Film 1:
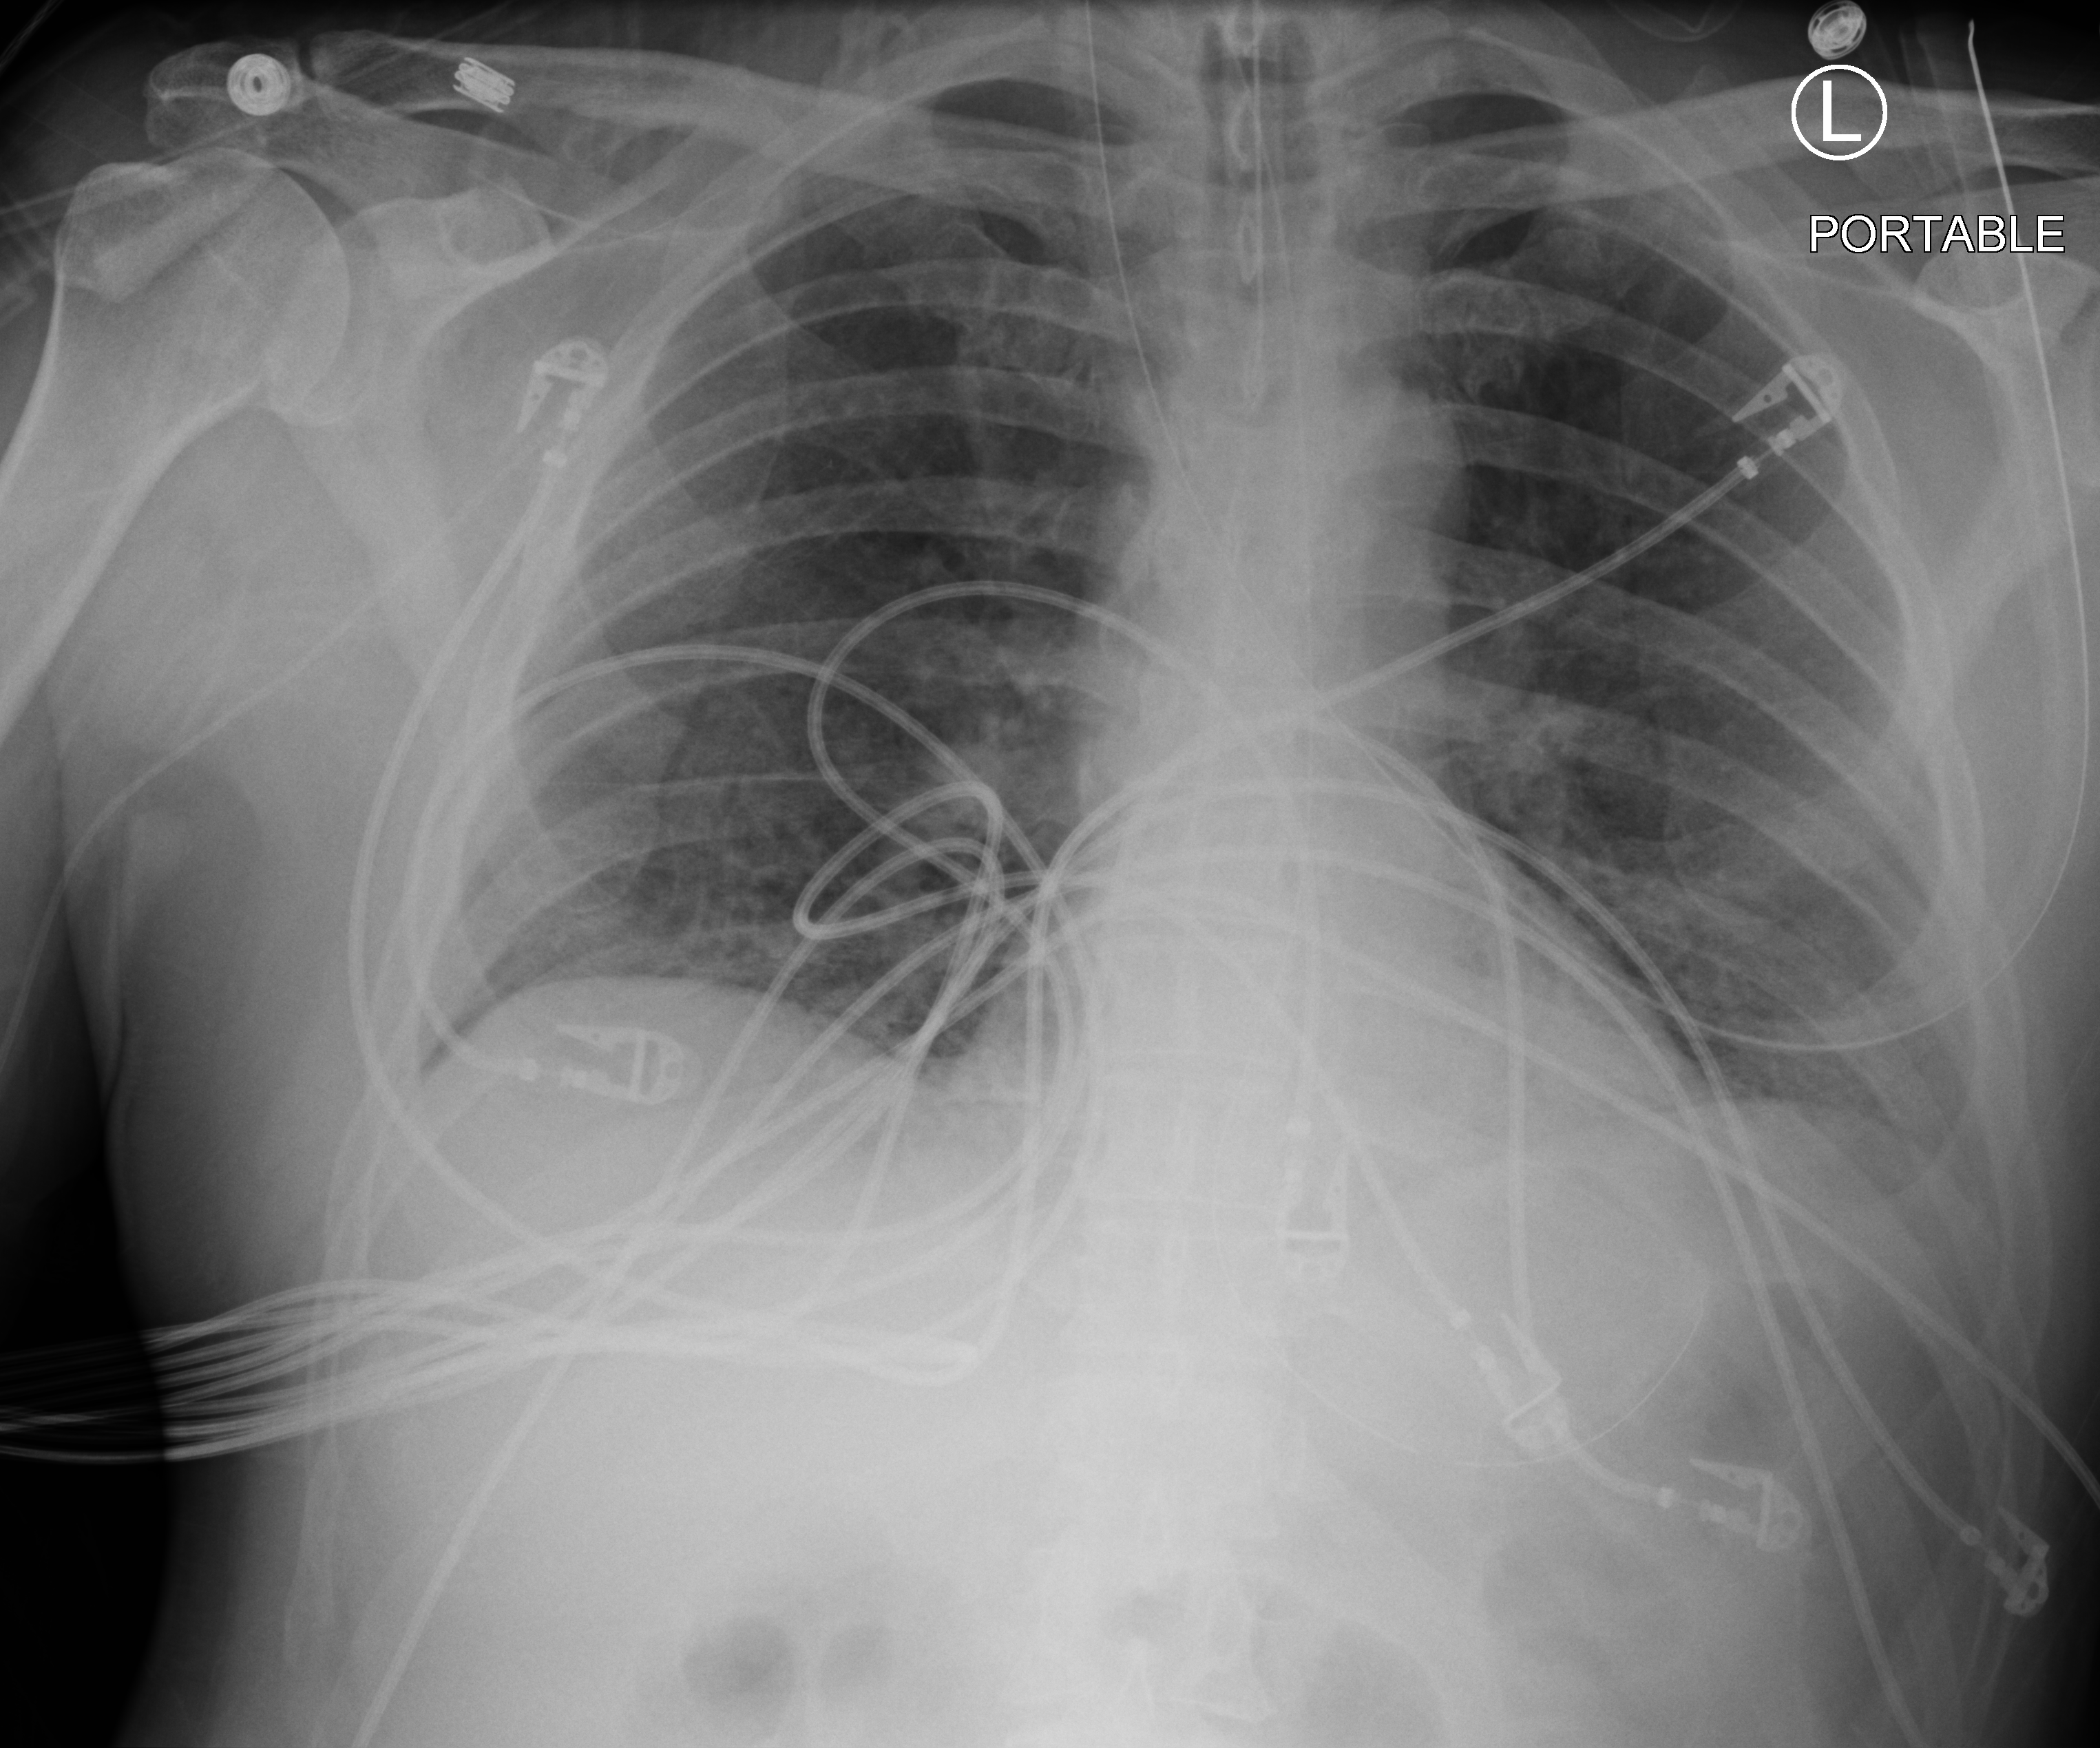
Chest X-ray, frontal view.
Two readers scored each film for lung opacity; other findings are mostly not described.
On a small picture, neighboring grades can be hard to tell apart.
Right lung: ground-glass opacity, involving up to 50% (readers differ). Left lung: ground-glass opacity, involving under 25%.
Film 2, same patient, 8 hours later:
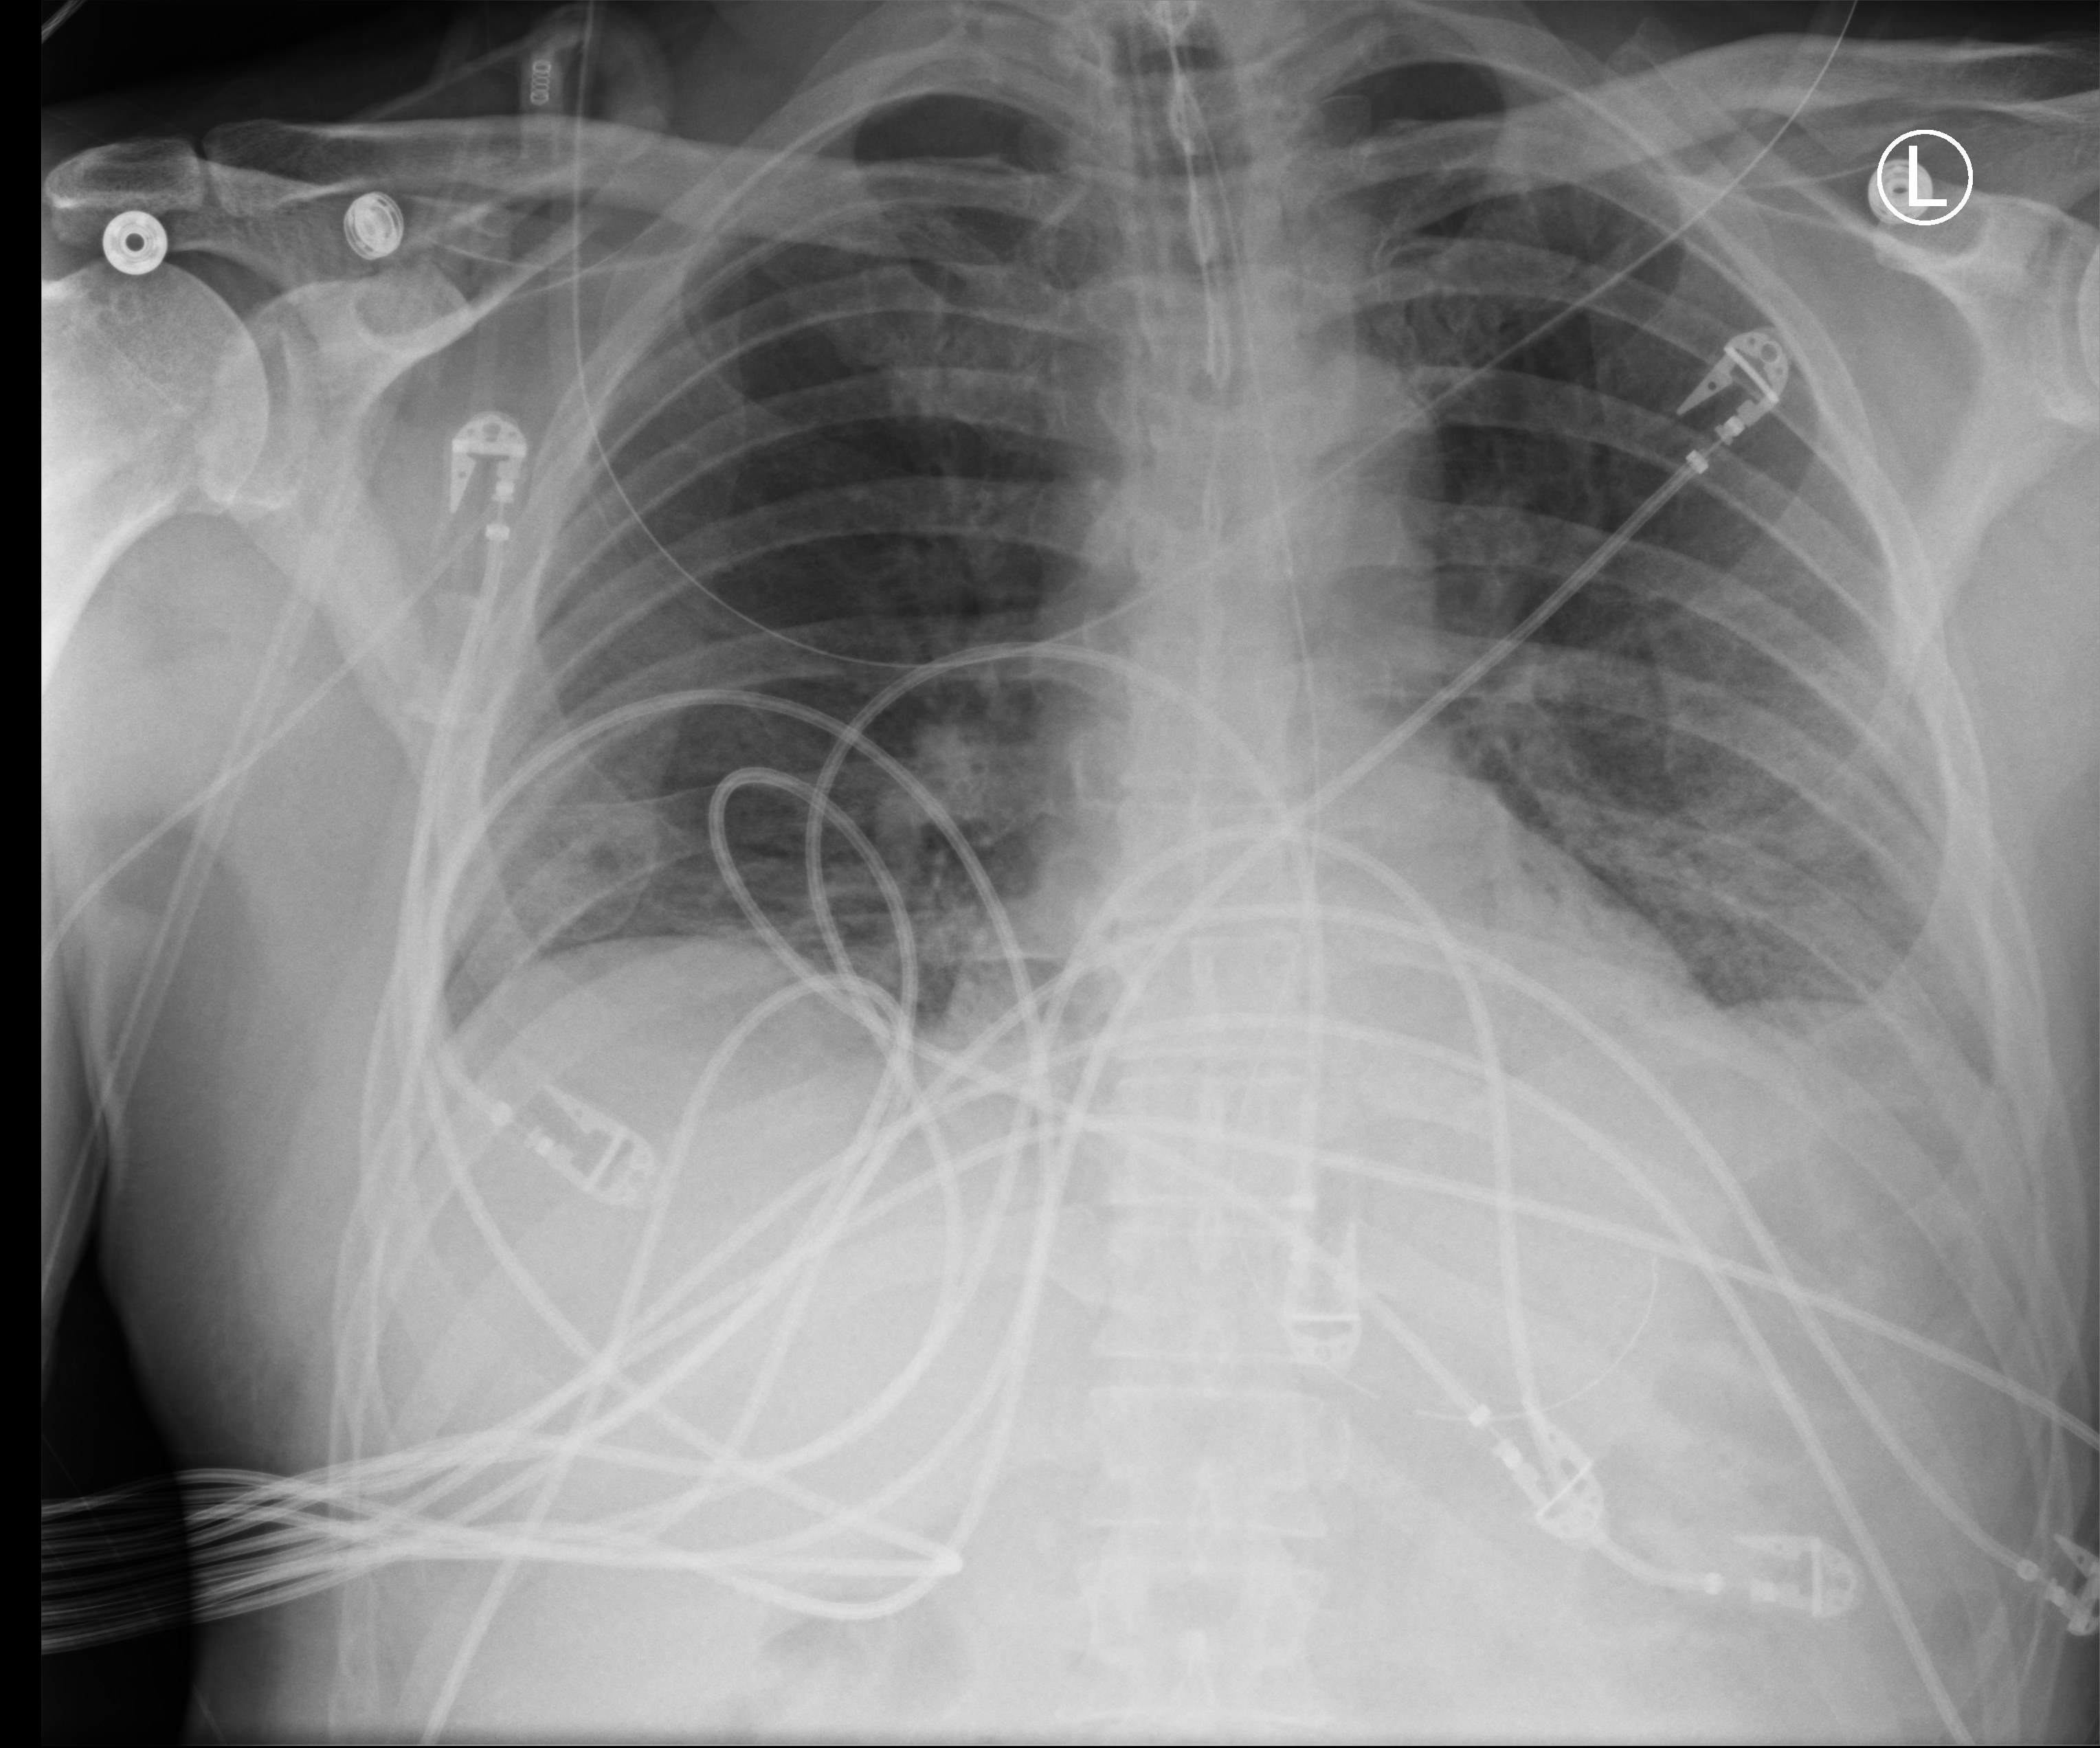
Right lung: ground-glass opacity, involving under 25%. Left lung: ground-glass opacity, involving 25–50%.
Mean total extent rose from 2.5 of 8 on the first film to 3 on the last.